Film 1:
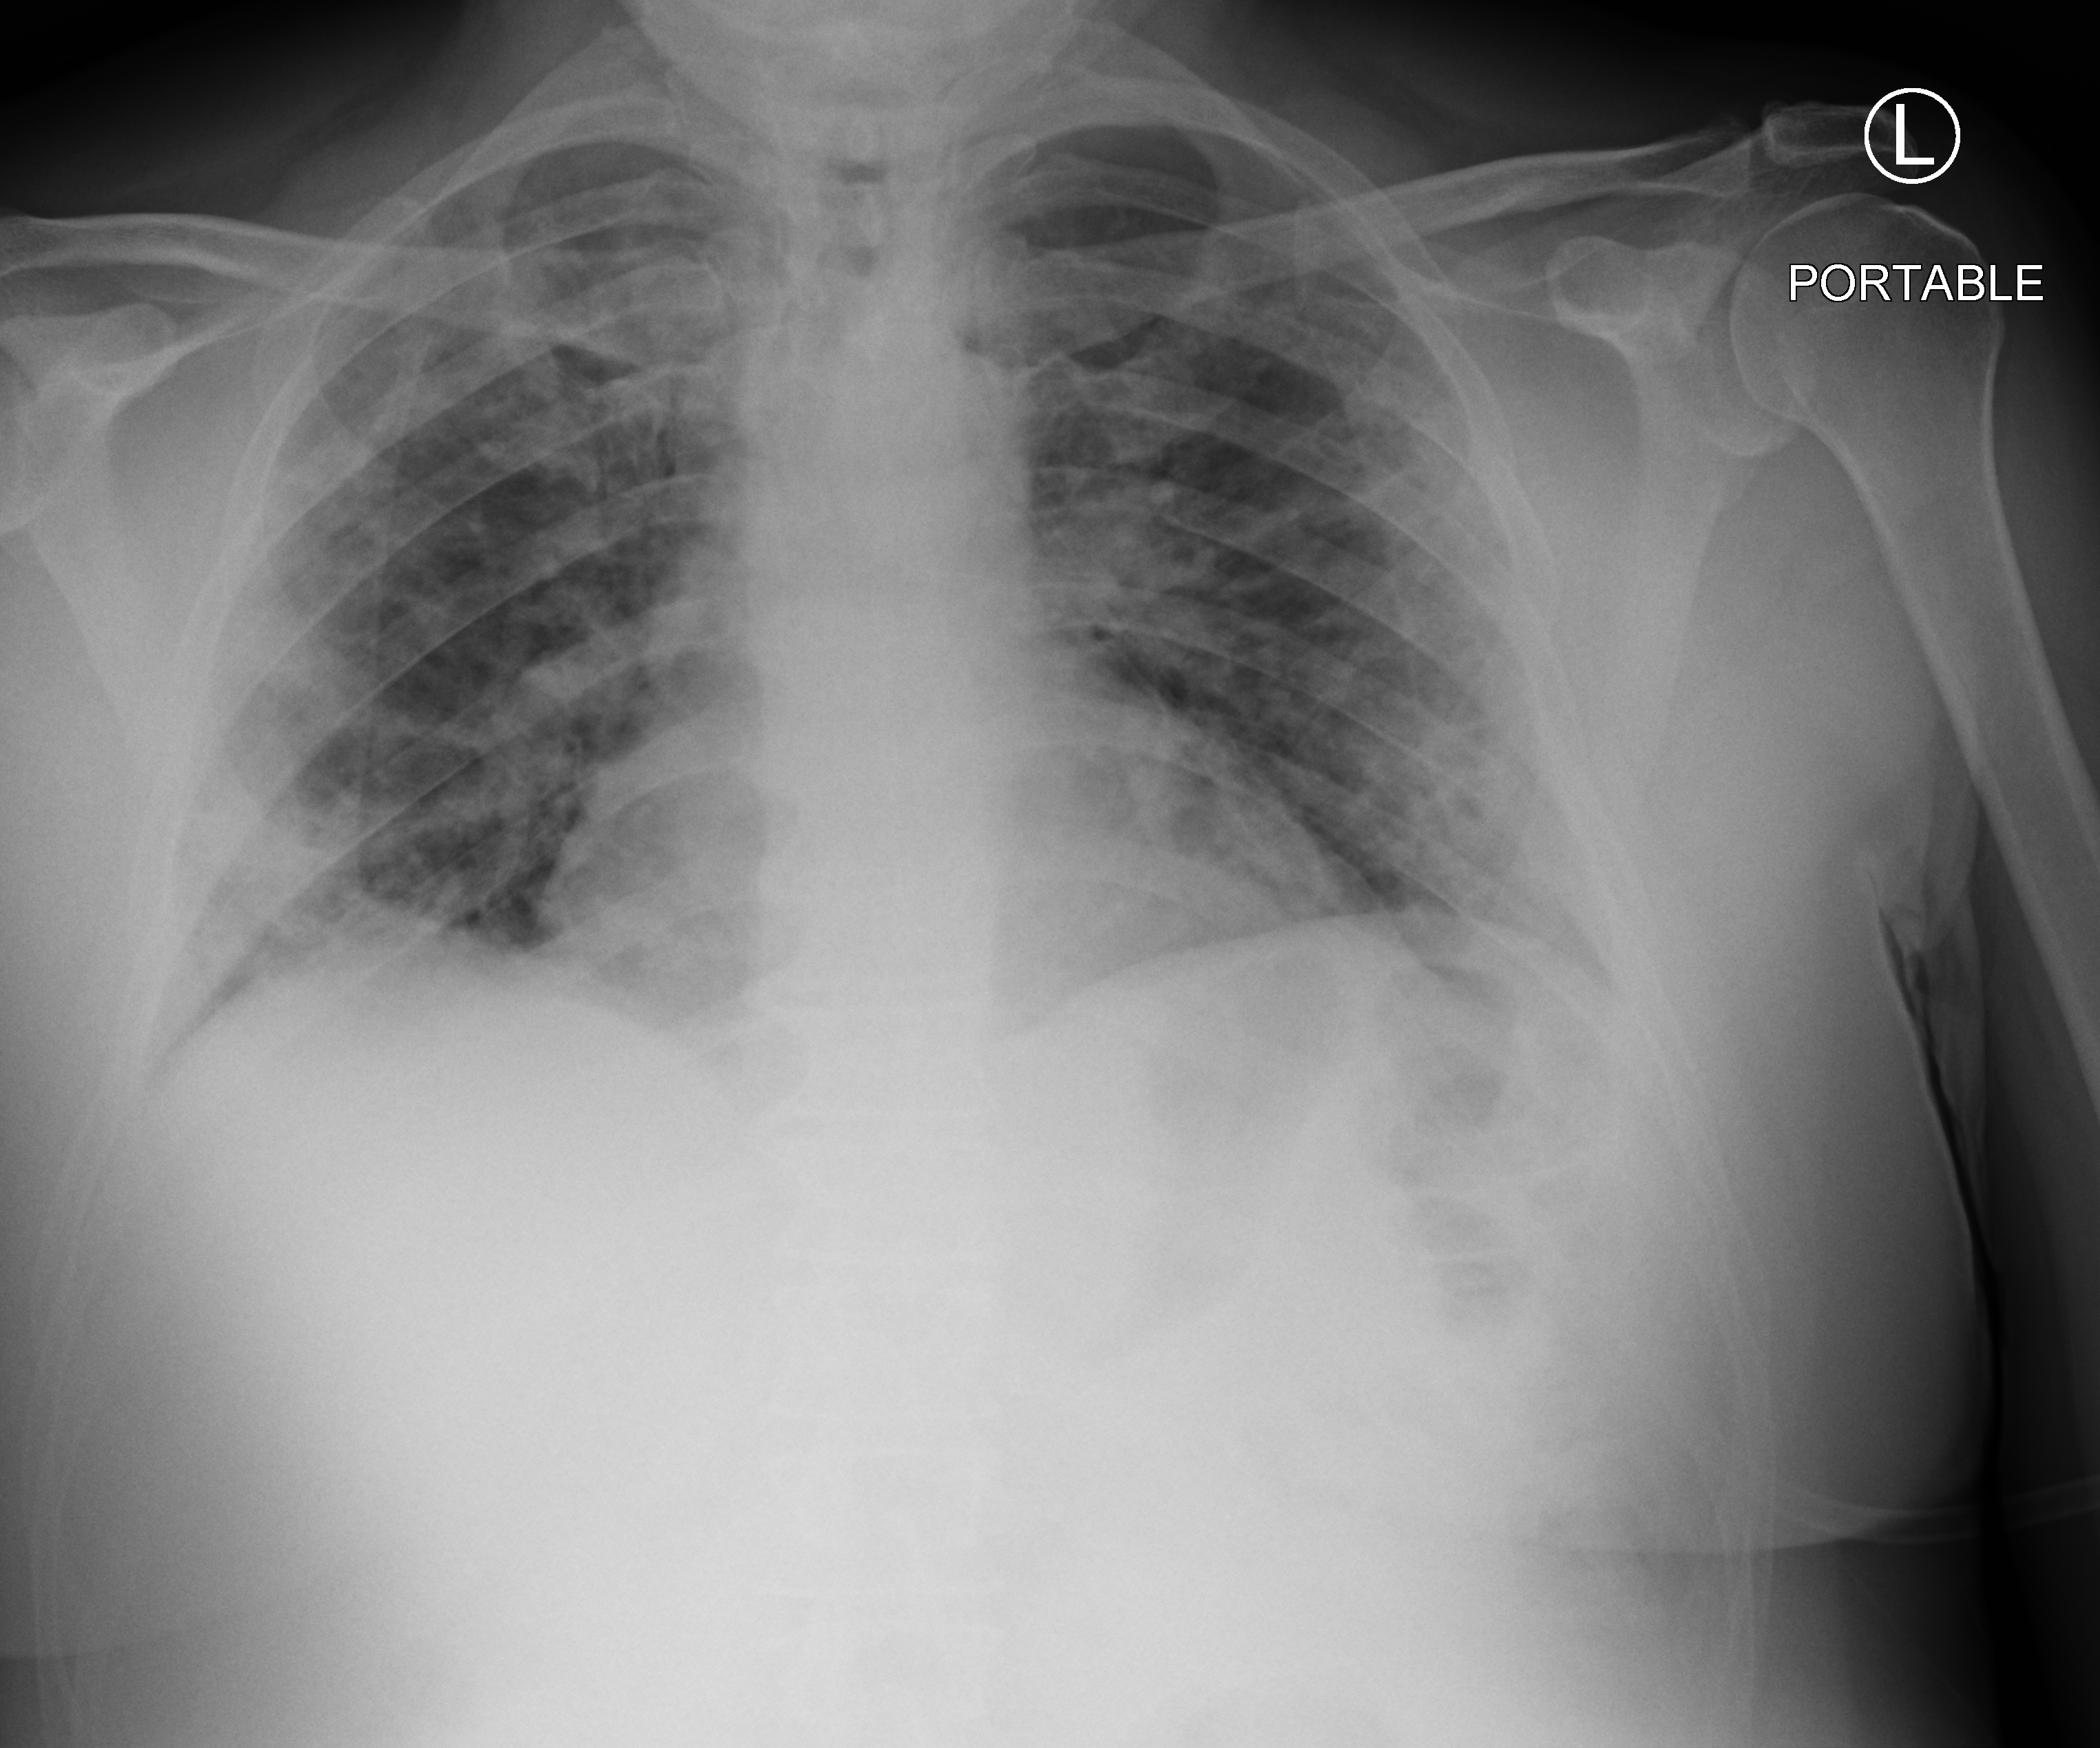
Frontal chest film.
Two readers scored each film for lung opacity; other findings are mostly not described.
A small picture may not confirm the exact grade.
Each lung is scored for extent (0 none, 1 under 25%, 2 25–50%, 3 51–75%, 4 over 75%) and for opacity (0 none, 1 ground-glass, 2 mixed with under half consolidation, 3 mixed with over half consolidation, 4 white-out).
{"reads": [{"right_extent": 3, "right_opacity": 2, "left_extent": 2, "left_opacity": 1}, {"right_extent": 4, "right_opacity": 2, "left_extent": 3, "left_opacity": 2}]}
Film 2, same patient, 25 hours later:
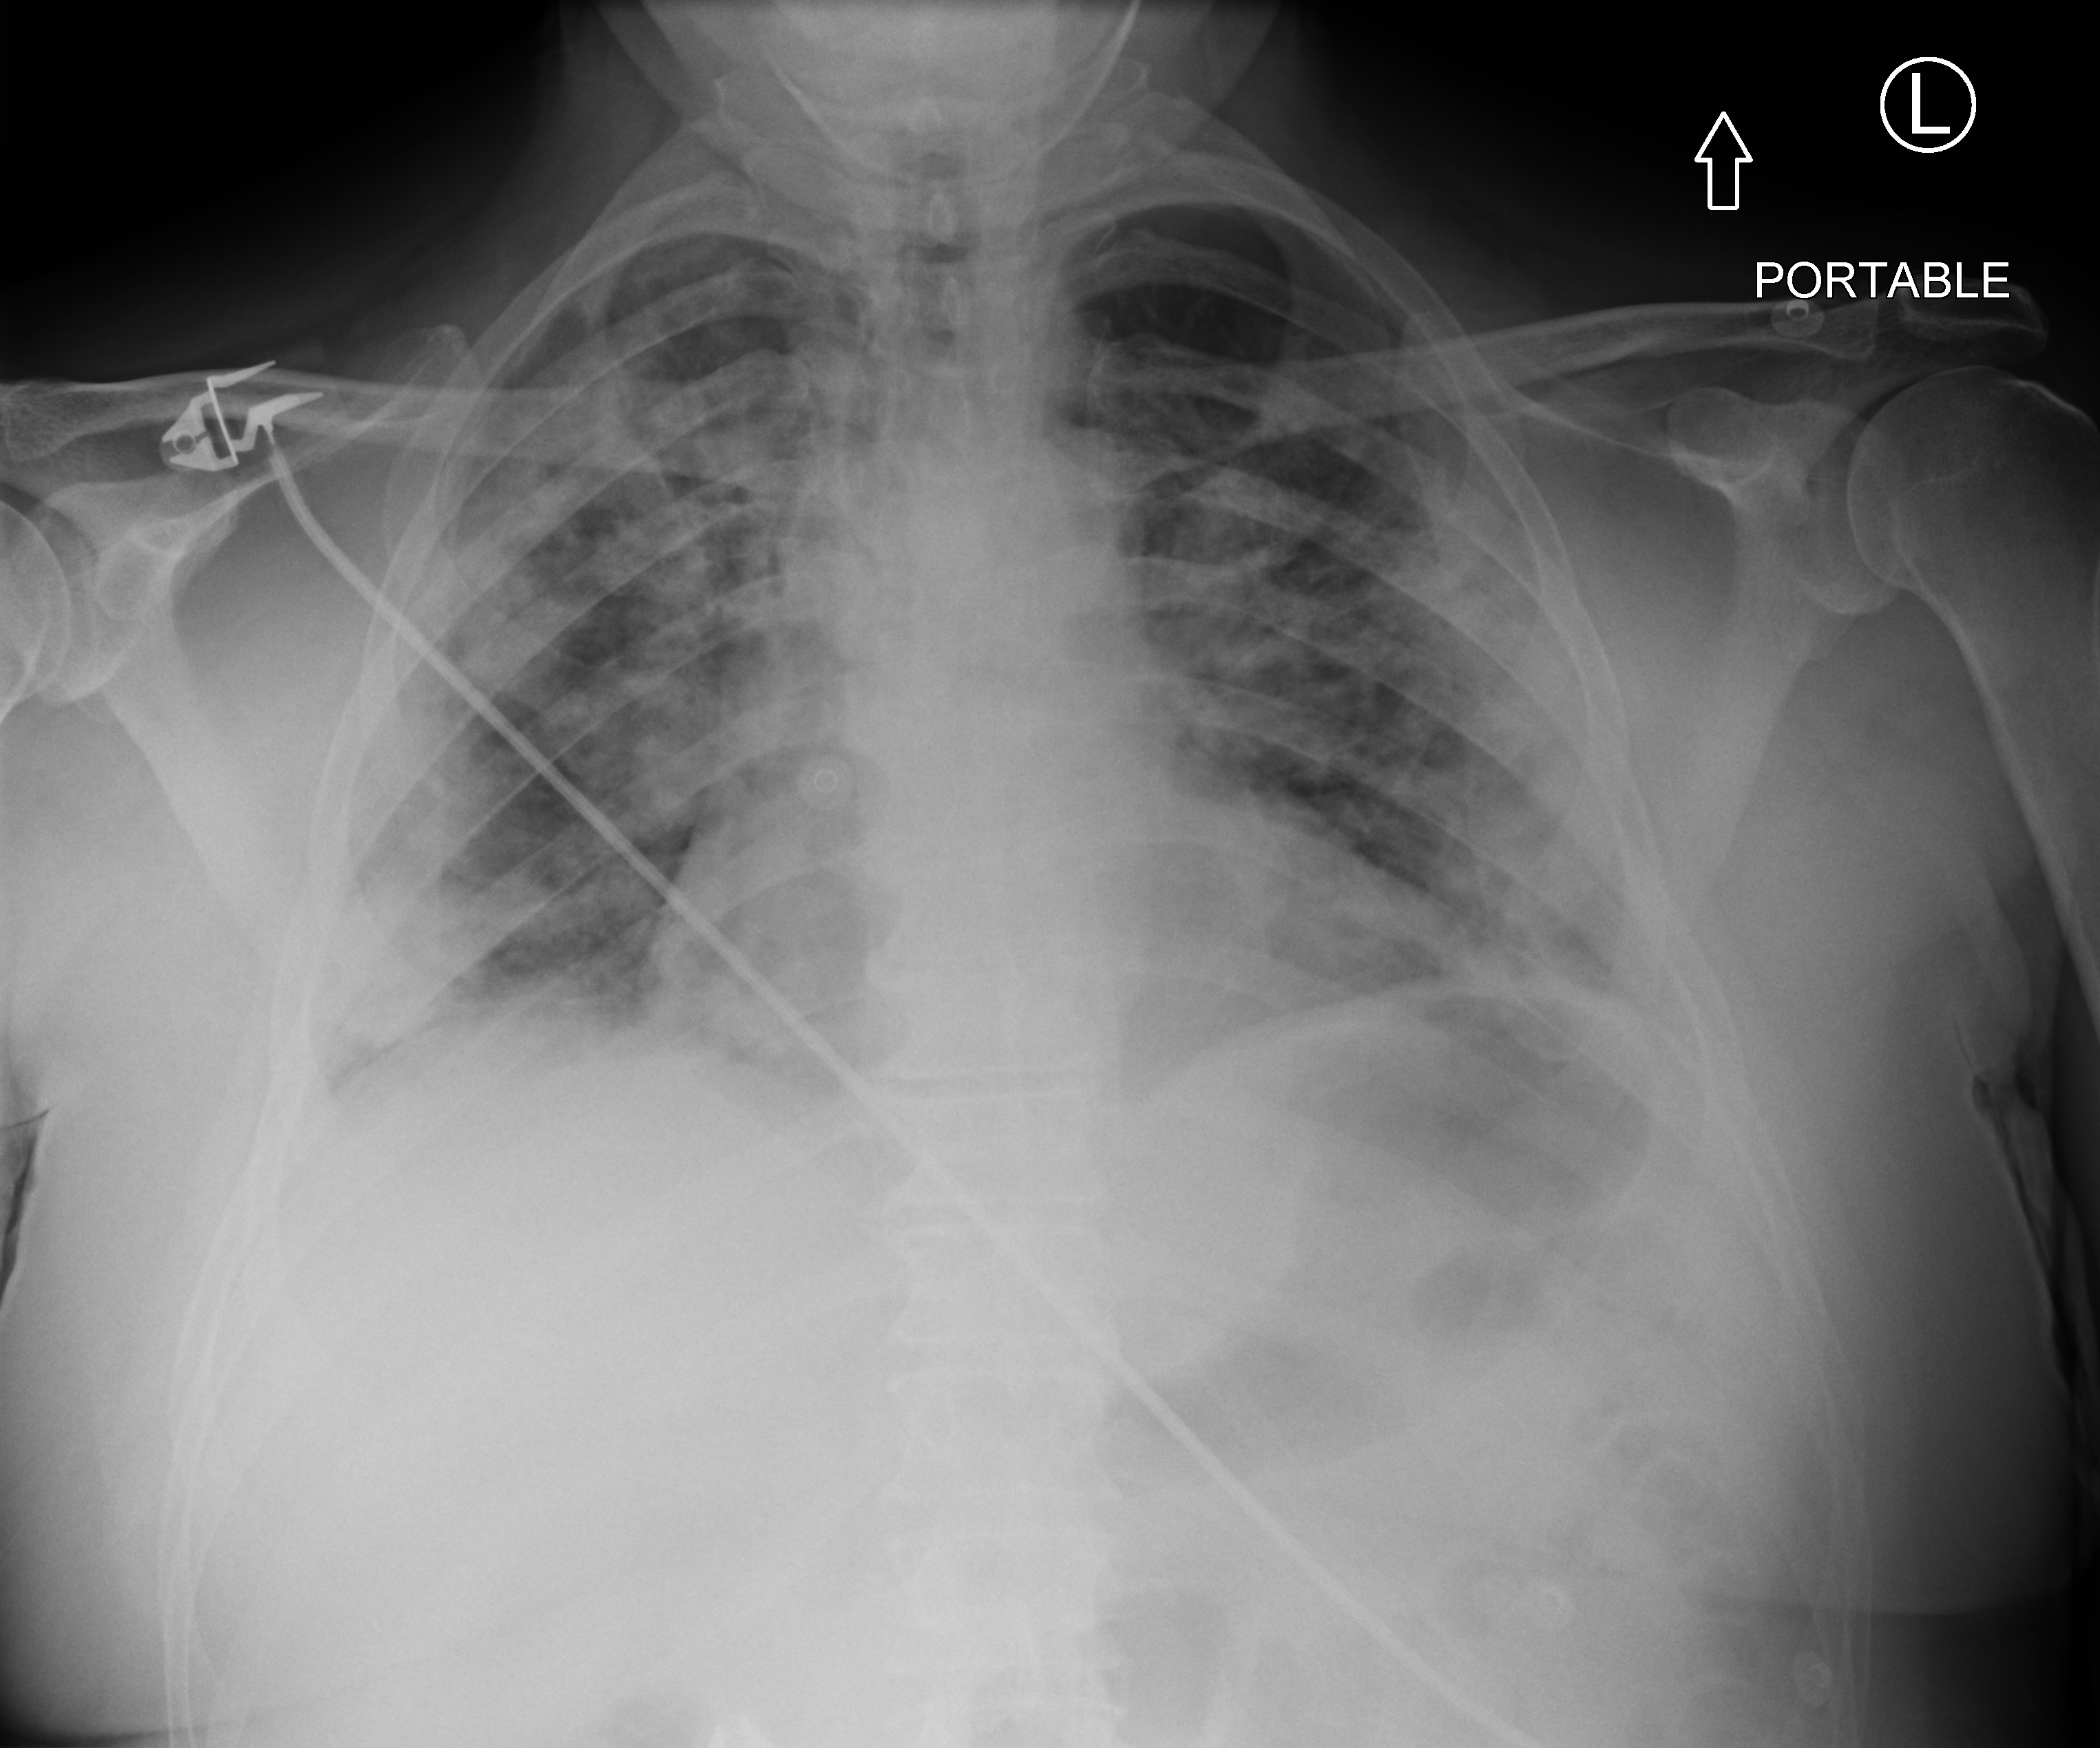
{"reads": [{"right_extent": 4, "right_opacity": 2, "left_extent": 4, "left_opacity": 2}, {"right_extent": 4, "right_opacity": 2, "left_extent": 4, "left_opacity": 2}]}
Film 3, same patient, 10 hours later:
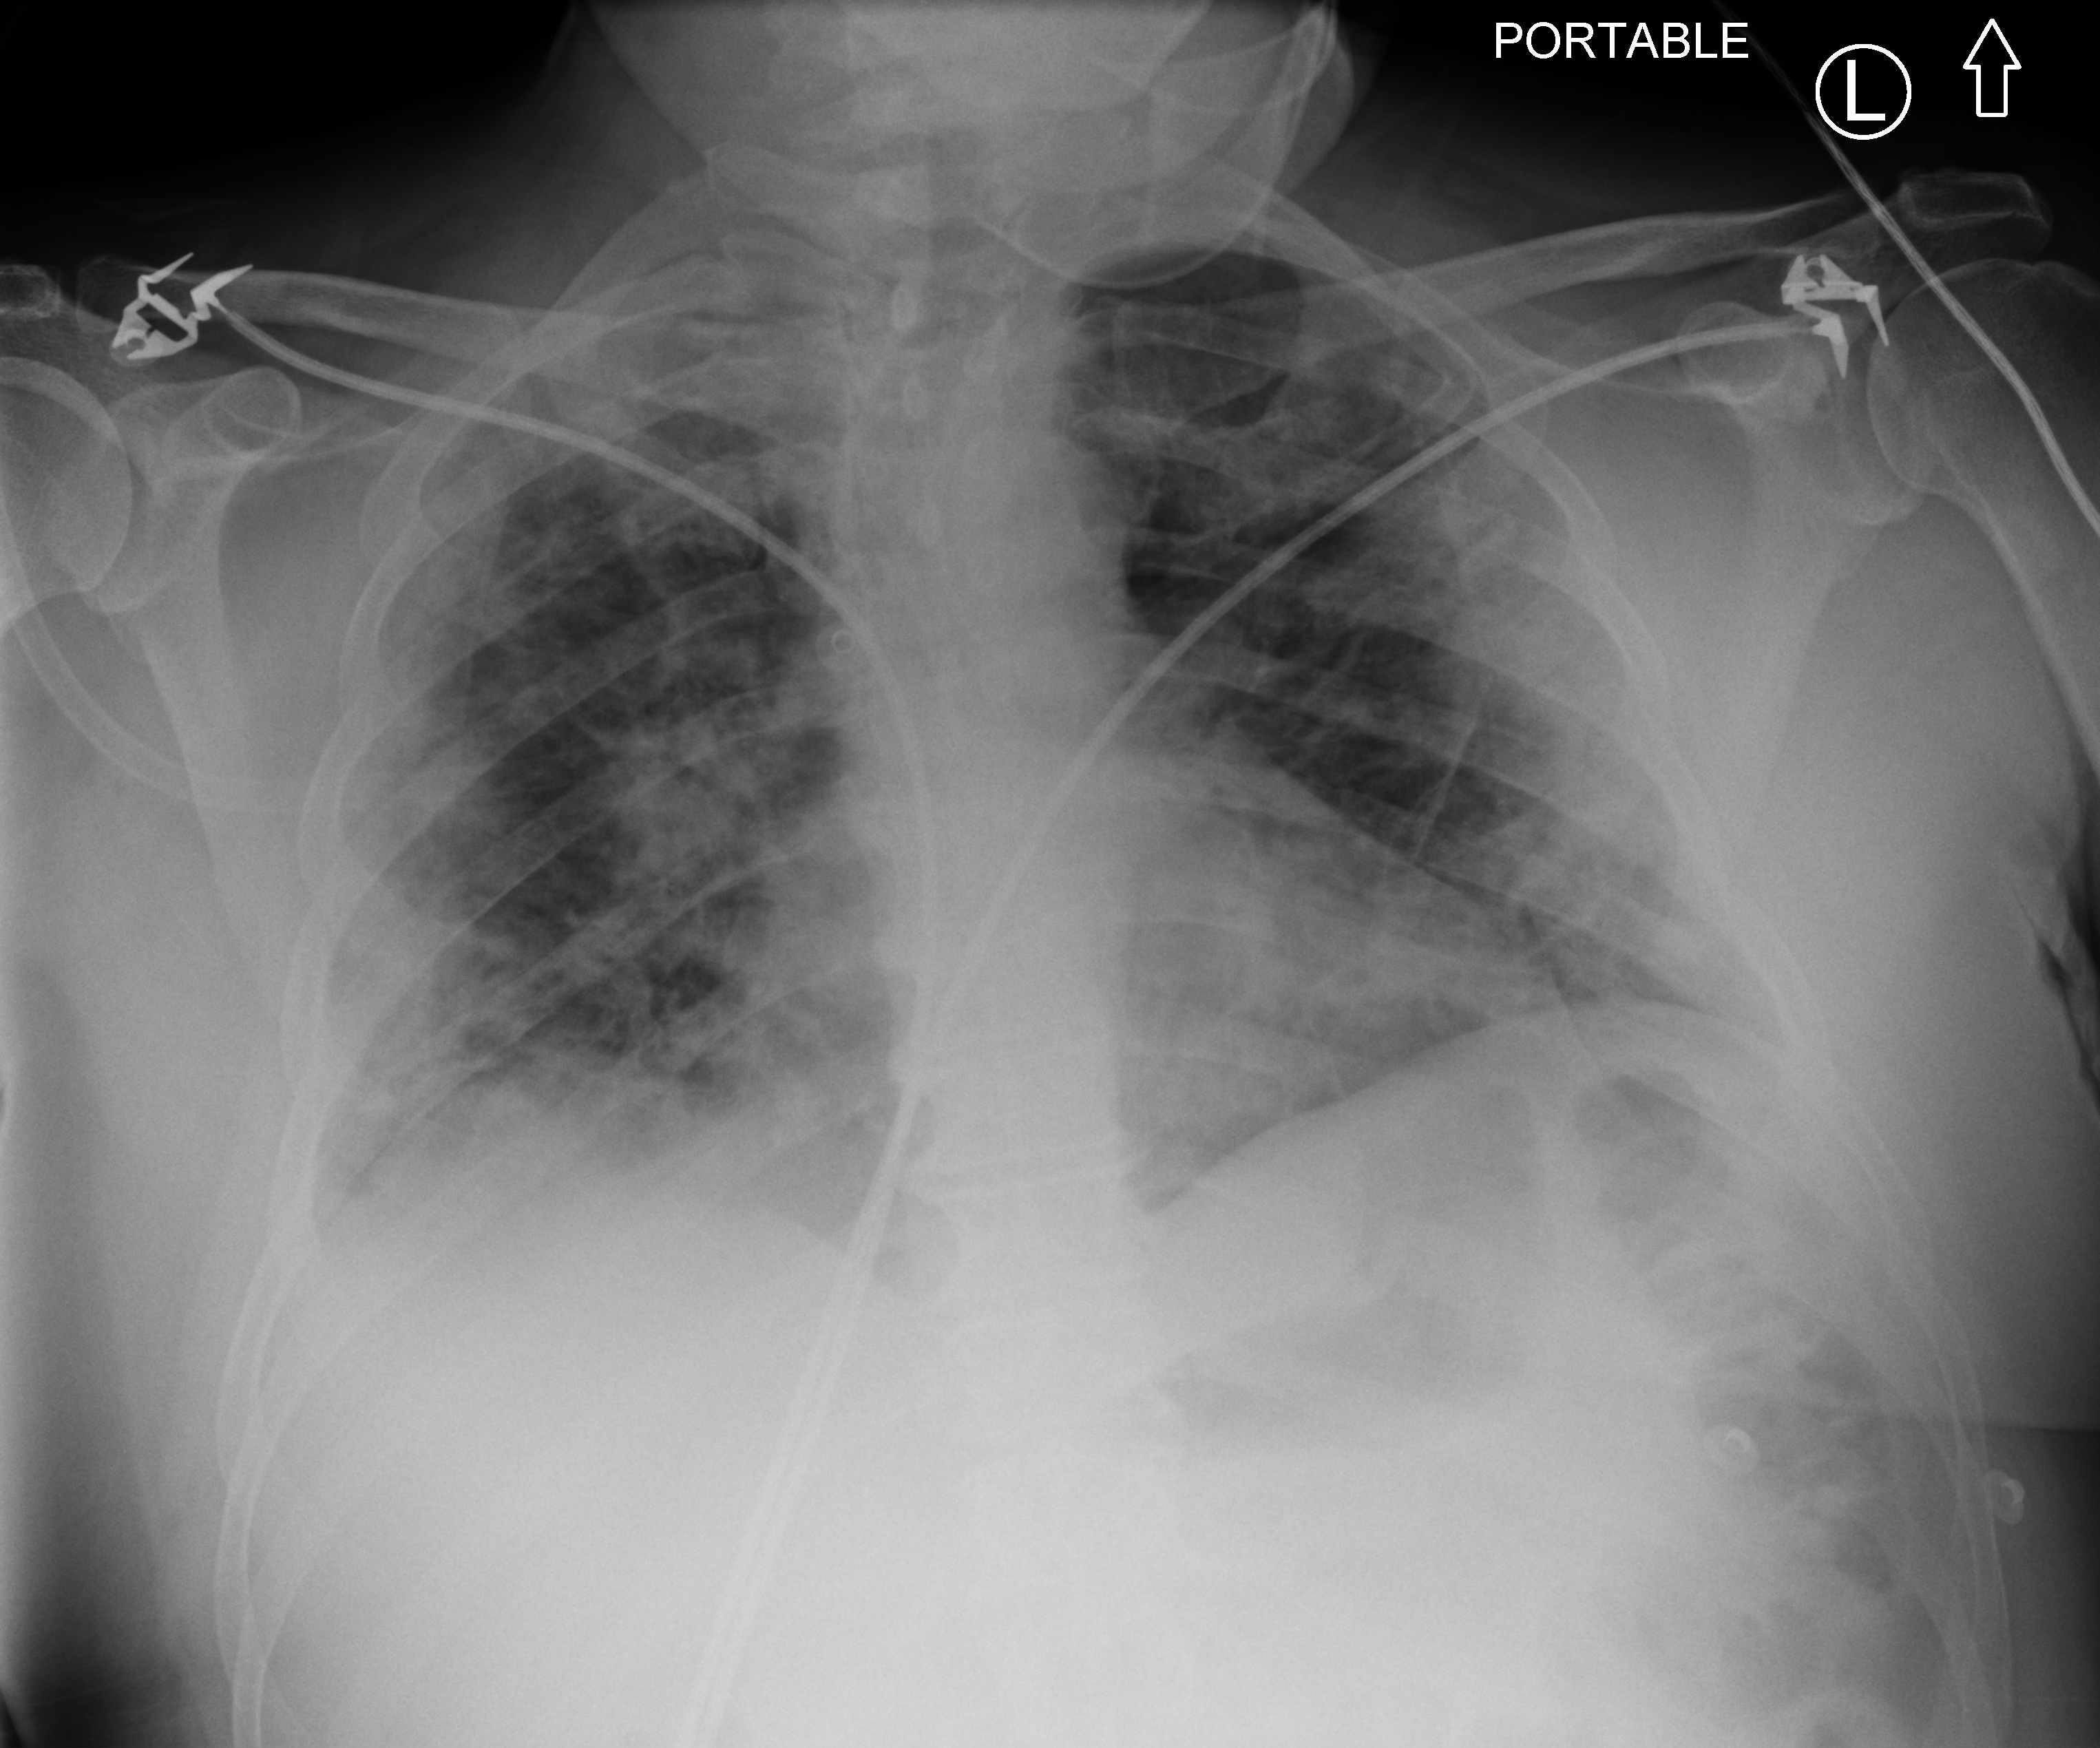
{"reads": [{"right_extent": 3, "right_opacity": 2, "left_extent": 3, "left_opacity": 2}, {"right_extent": 4, "right_opacity": 2, "left_extent": 4, "left_opacity": 2}]}
From the first film to the last, mean total extent rose from 6 to 7 of 8.